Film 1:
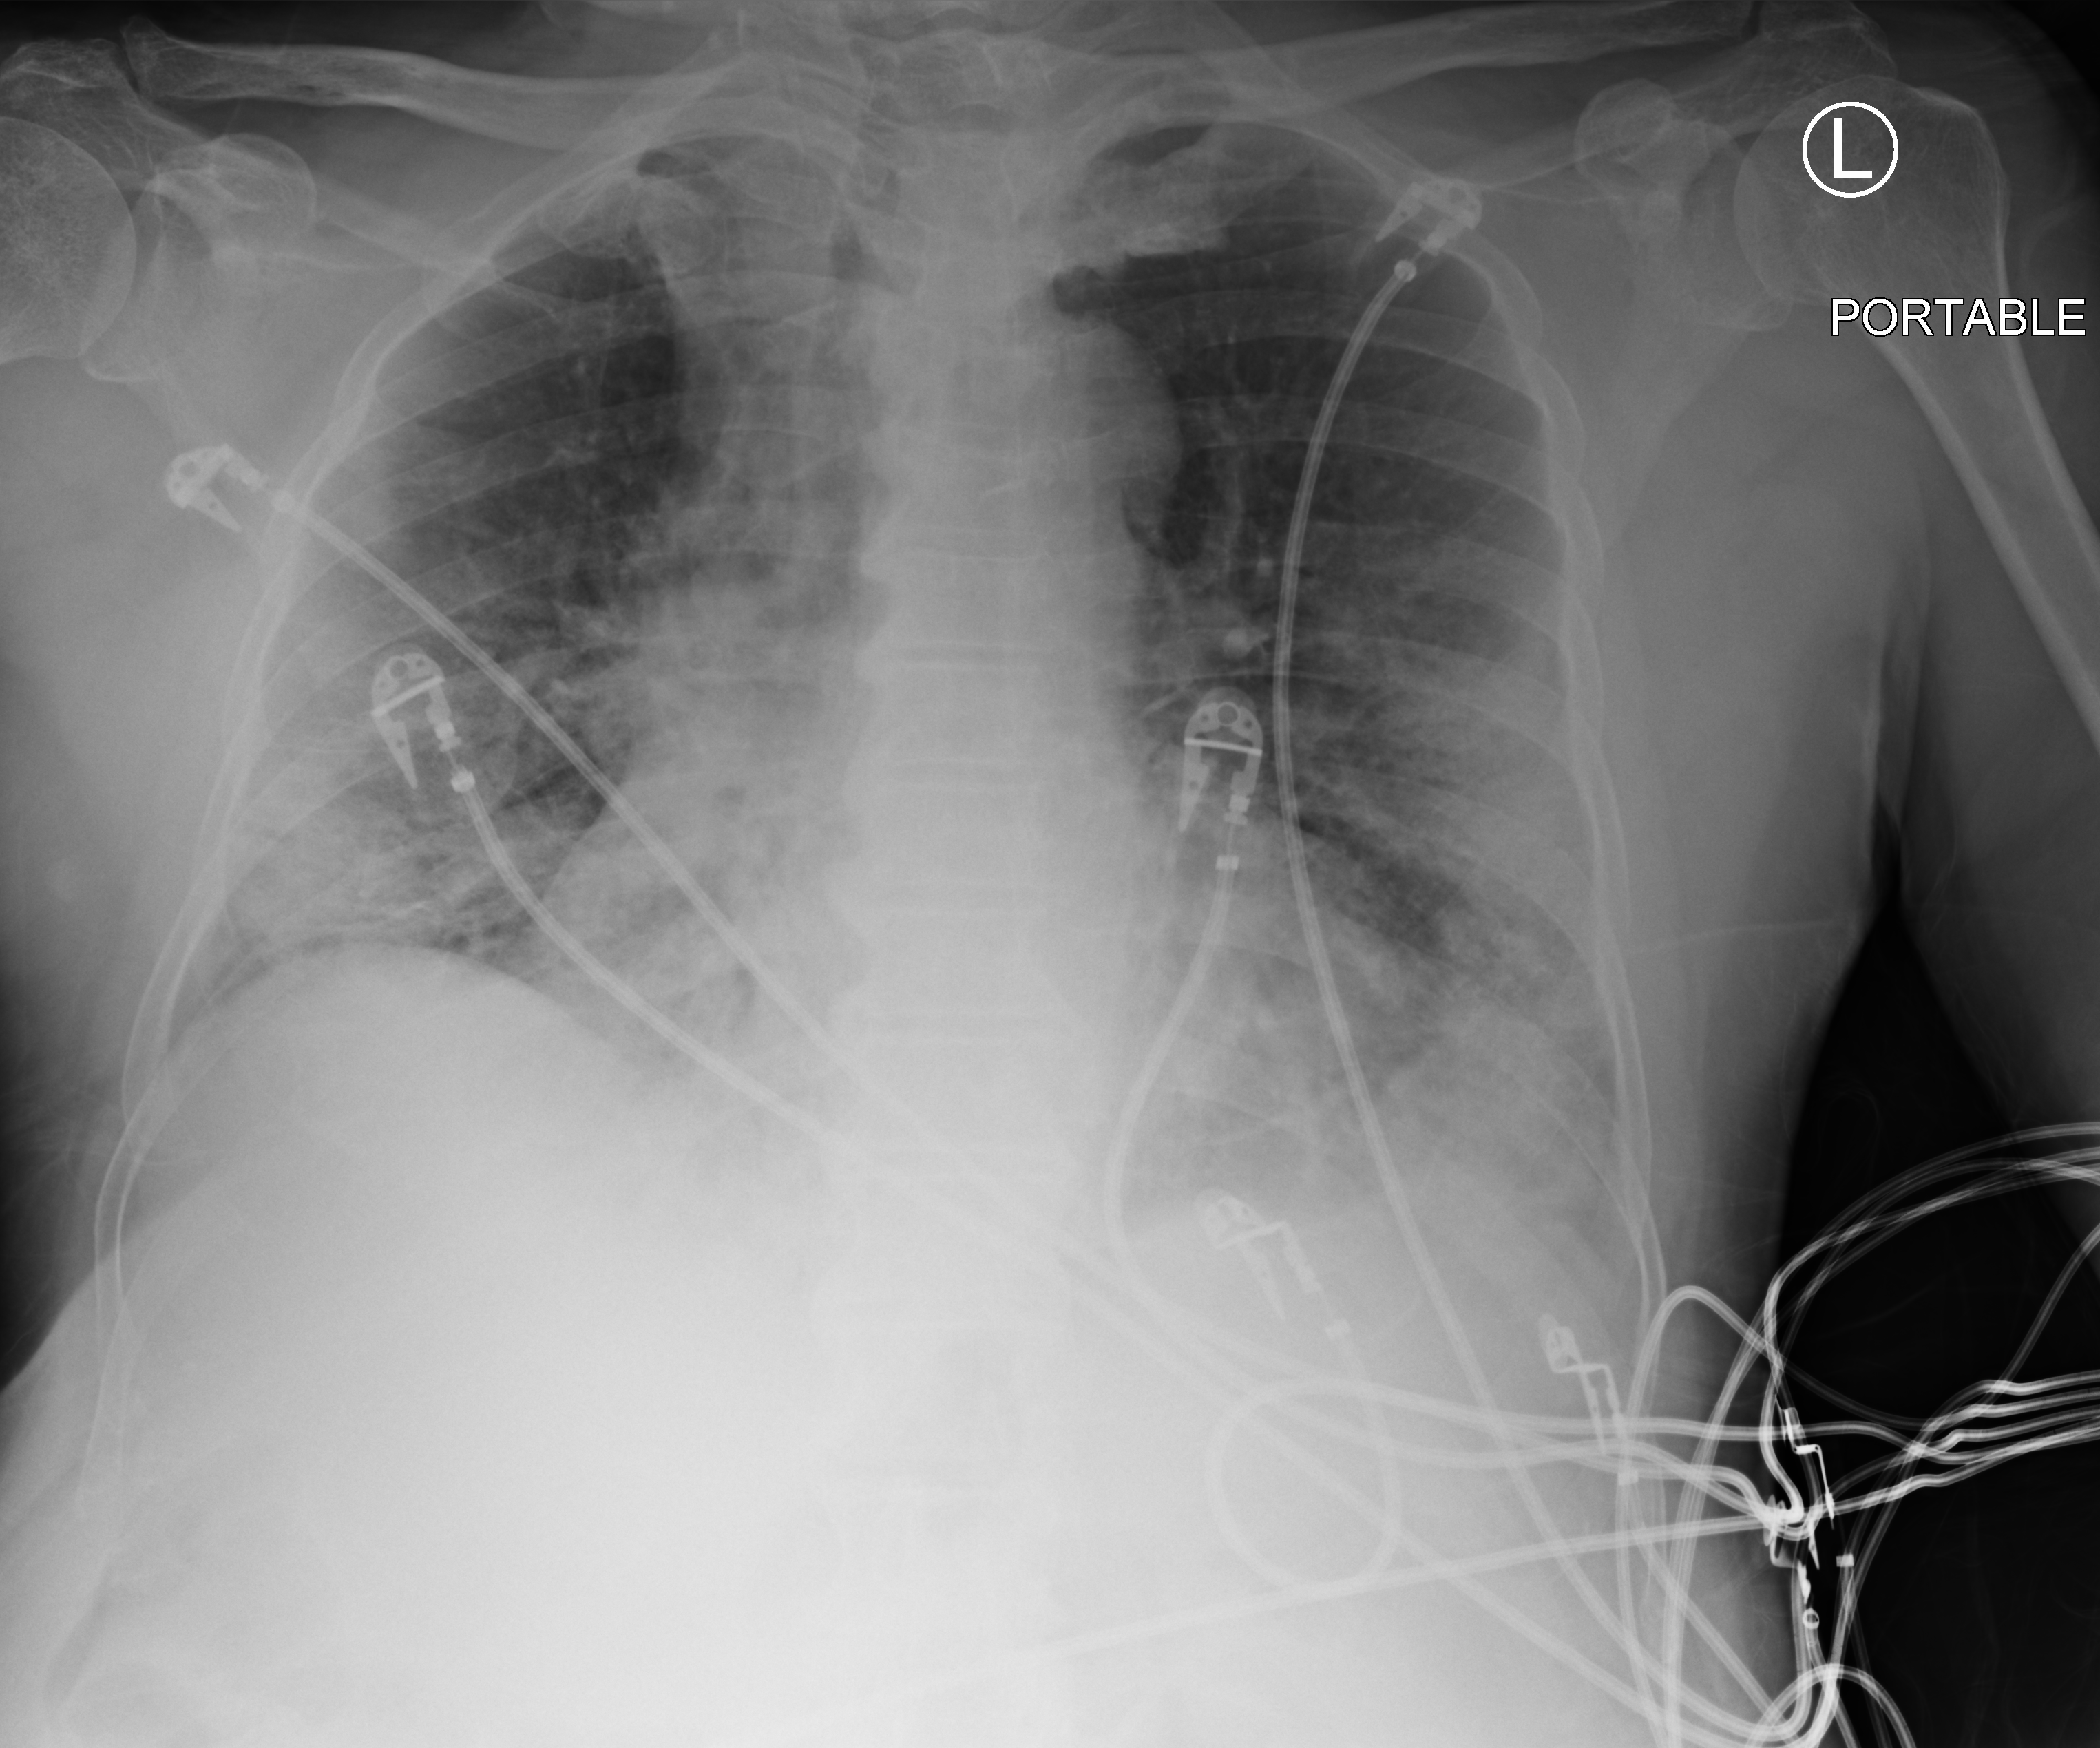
Frontal chest radiograph.
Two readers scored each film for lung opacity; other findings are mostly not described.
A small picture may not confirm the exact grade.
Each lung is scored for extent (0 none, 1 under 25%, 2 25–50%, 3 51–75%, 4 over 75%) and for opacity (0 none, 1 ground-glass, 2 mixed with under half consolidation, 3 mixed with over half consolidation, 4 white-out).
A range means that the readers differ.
Right lung extent 3, opacity 3; left lung extent 3, opacity 3. Mean totals: extent 6 of 8, opacity 6 of 8.
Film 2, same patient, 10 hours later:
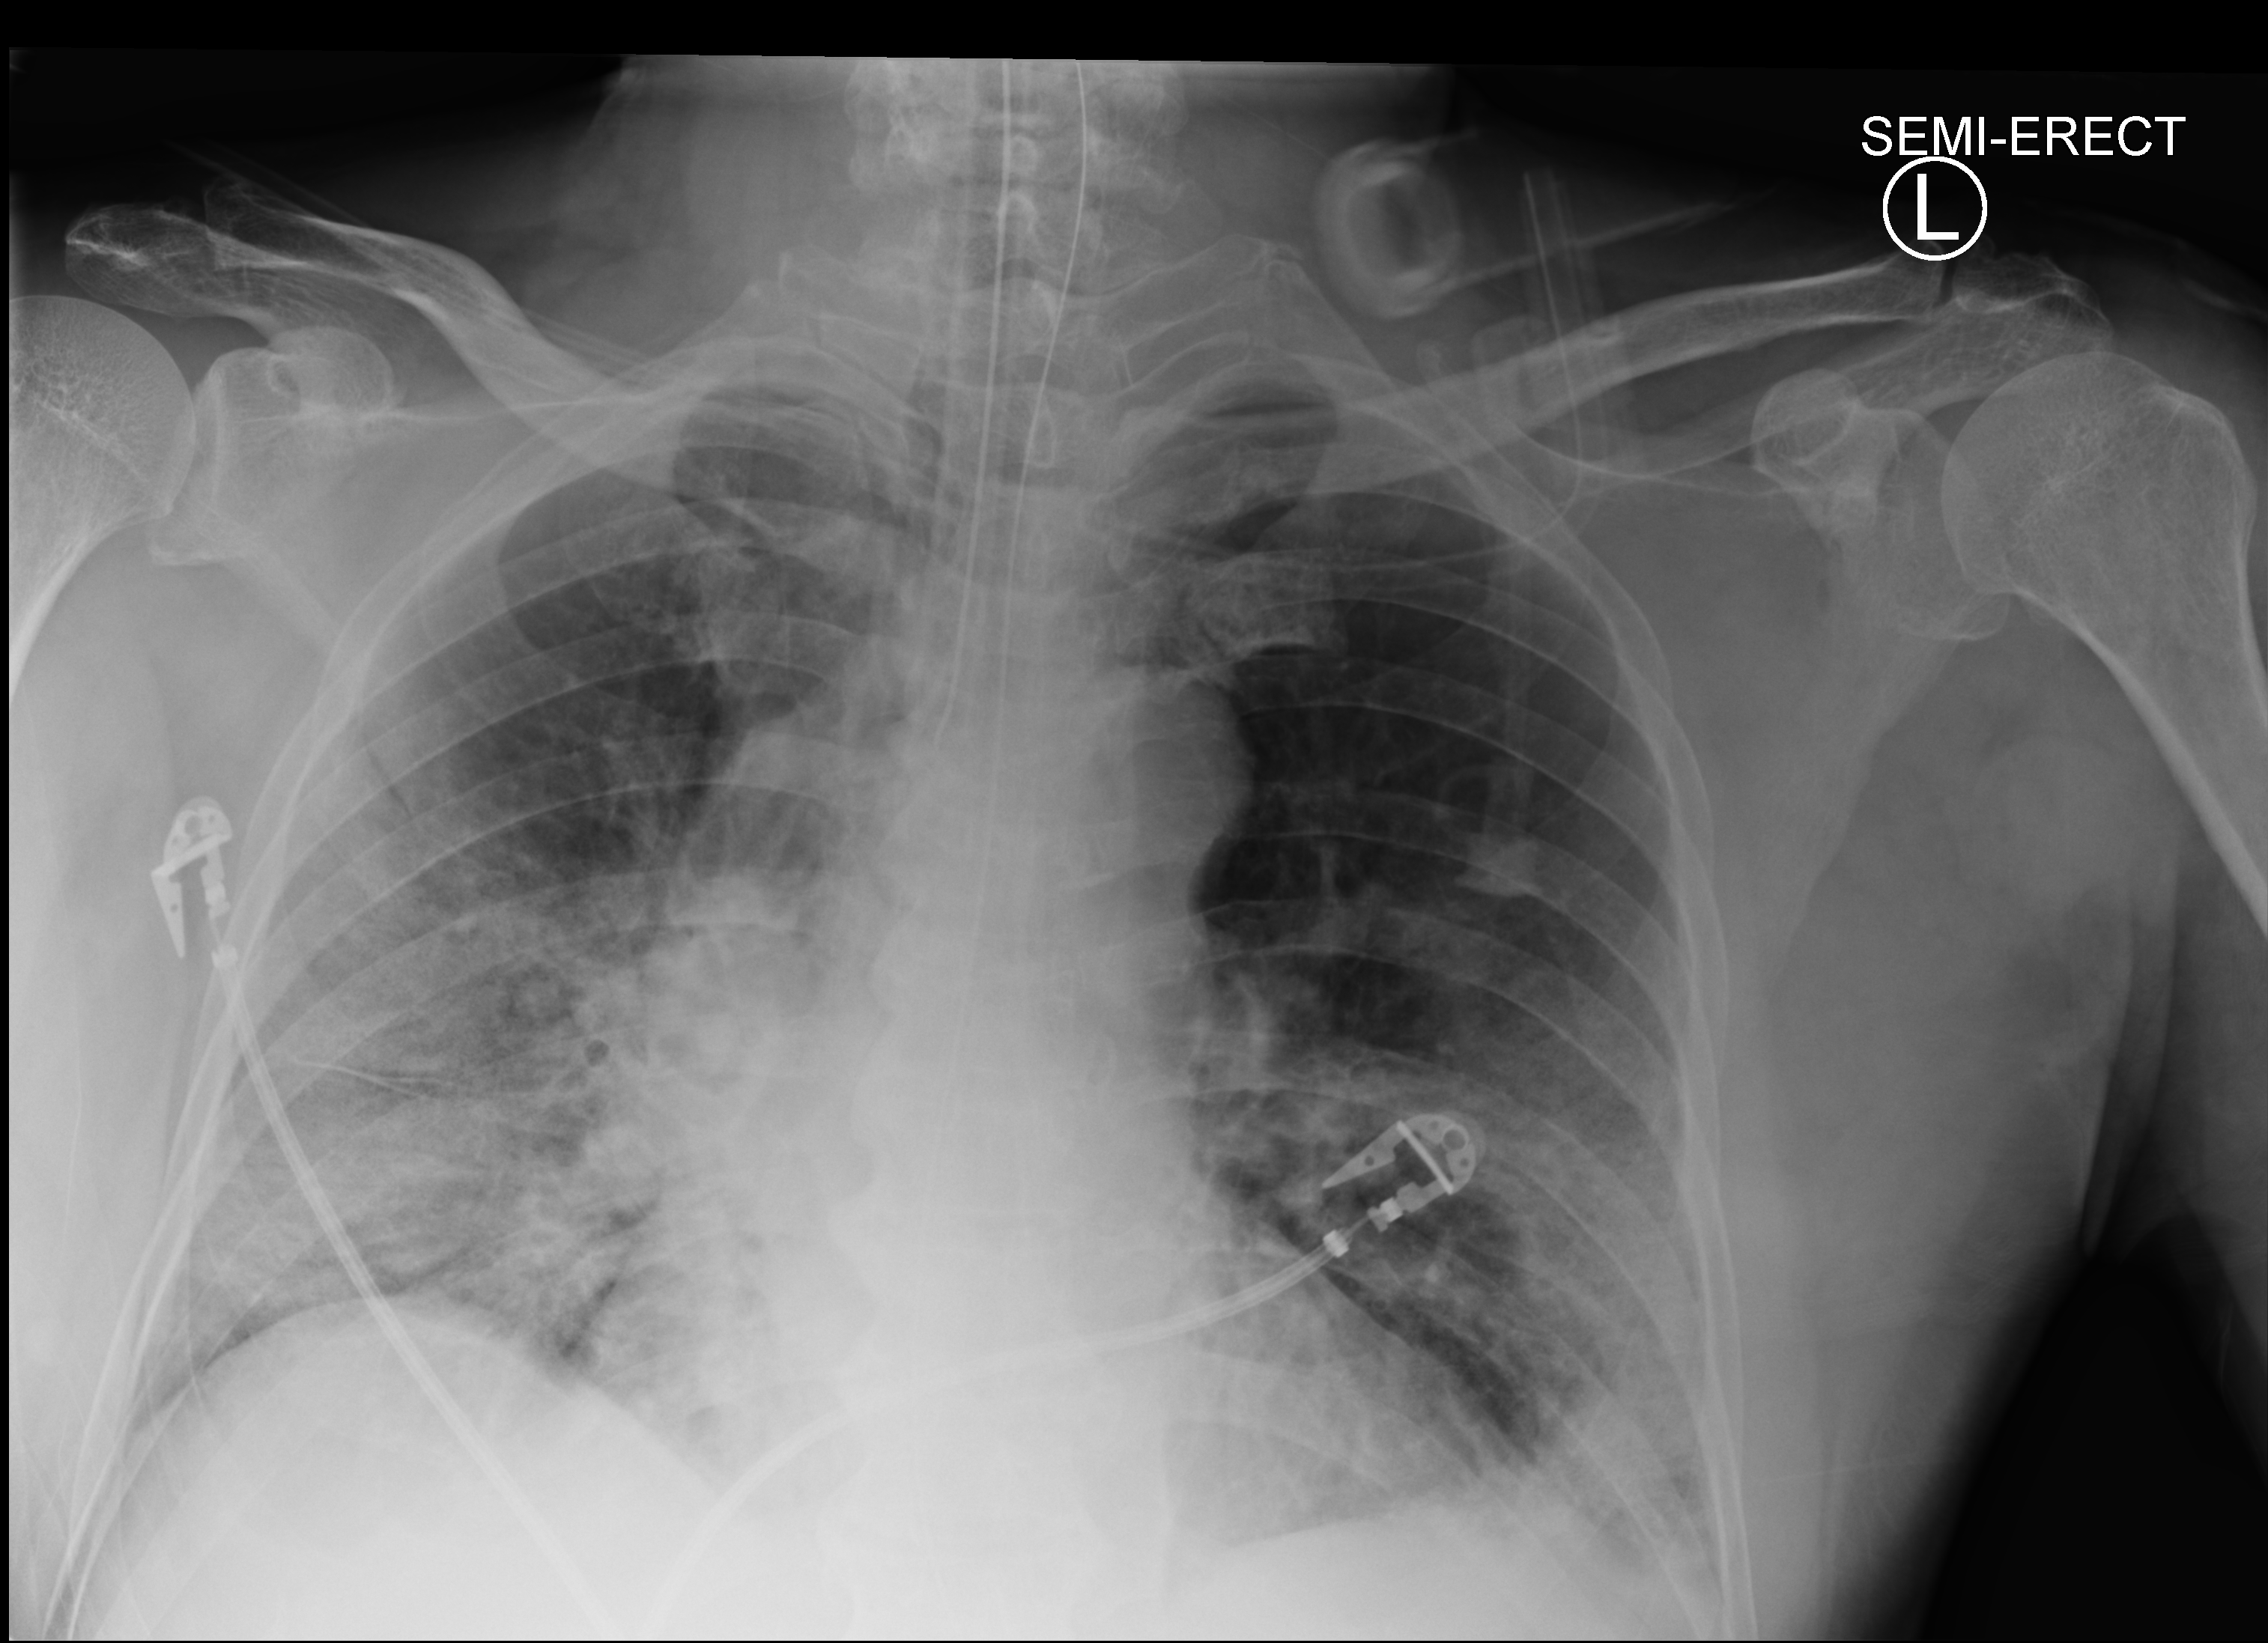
Right lung extent 3, opacity 3; left lung extent 2–3, opacity 2. Mean totals: extent 5.5 of 8, opacity 5 of 8.
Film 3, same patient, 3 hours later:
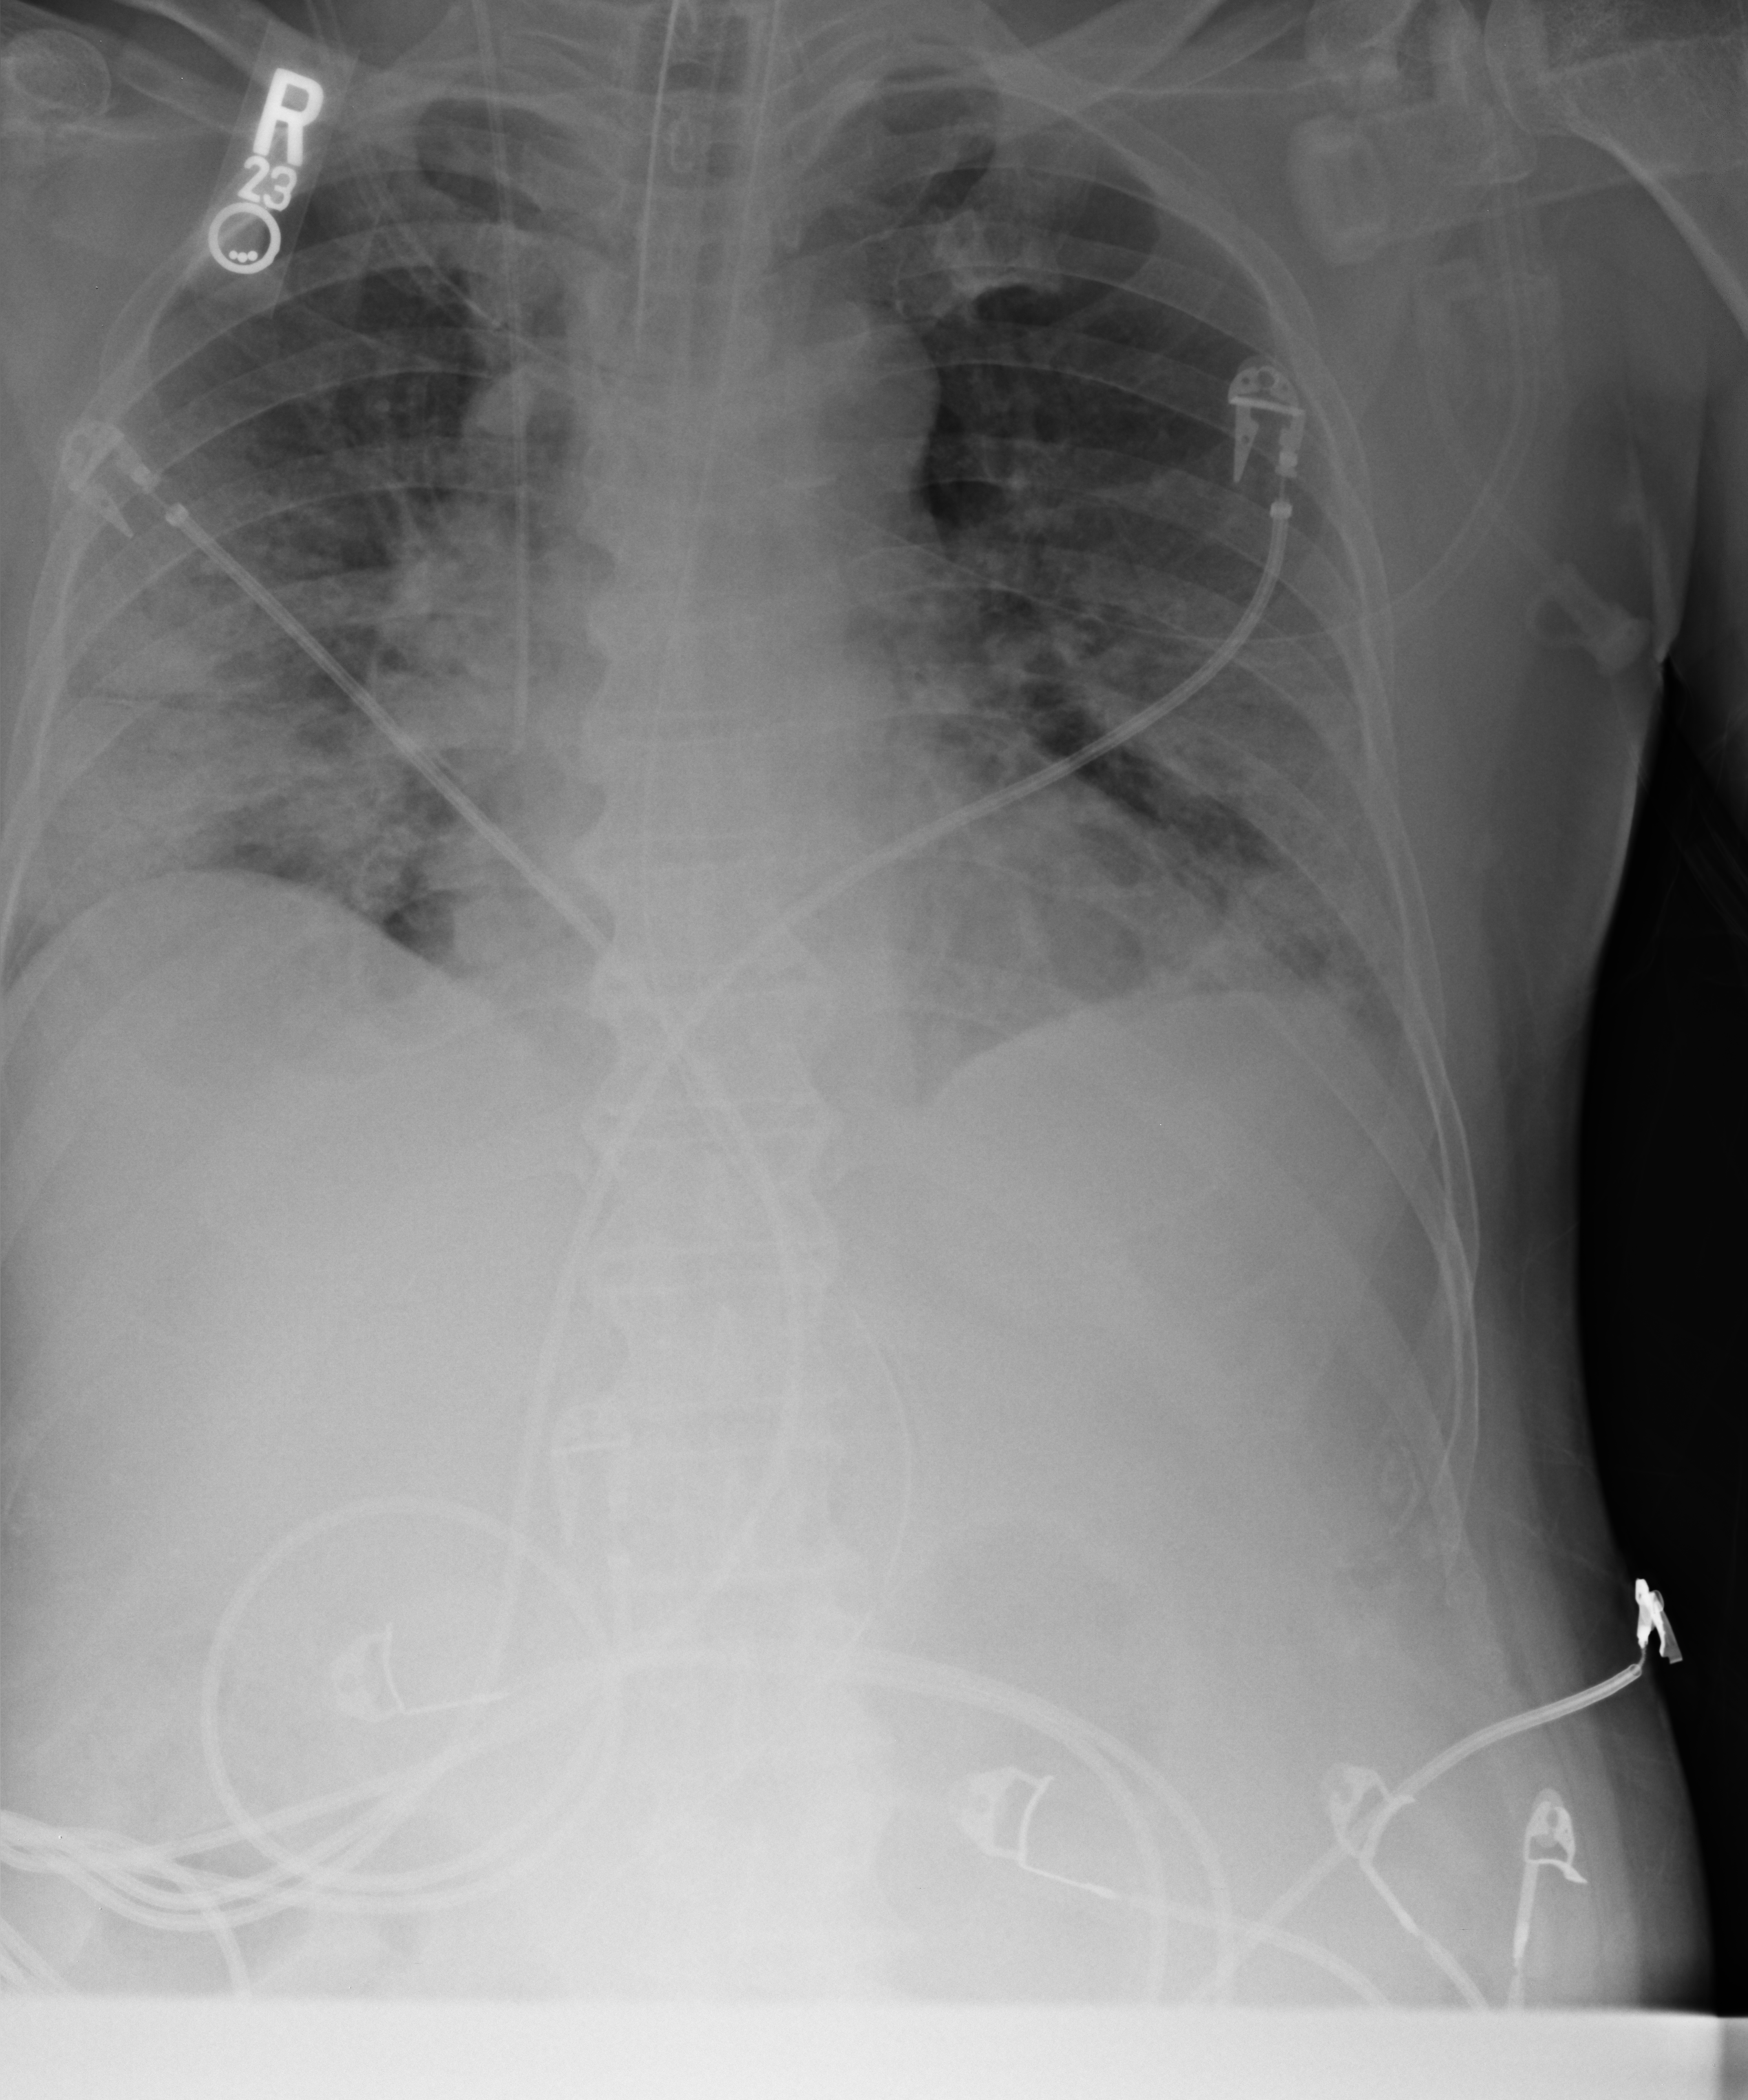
Right lung extent 4, opacity 3; left lung extent 3, opacity 2. Mean totals: extent 7 of 8, opacity 5 of 8.
Note: nasogastric tube present.
Mean total extent rose from 6 of 8 on the first film to 7 on the last.